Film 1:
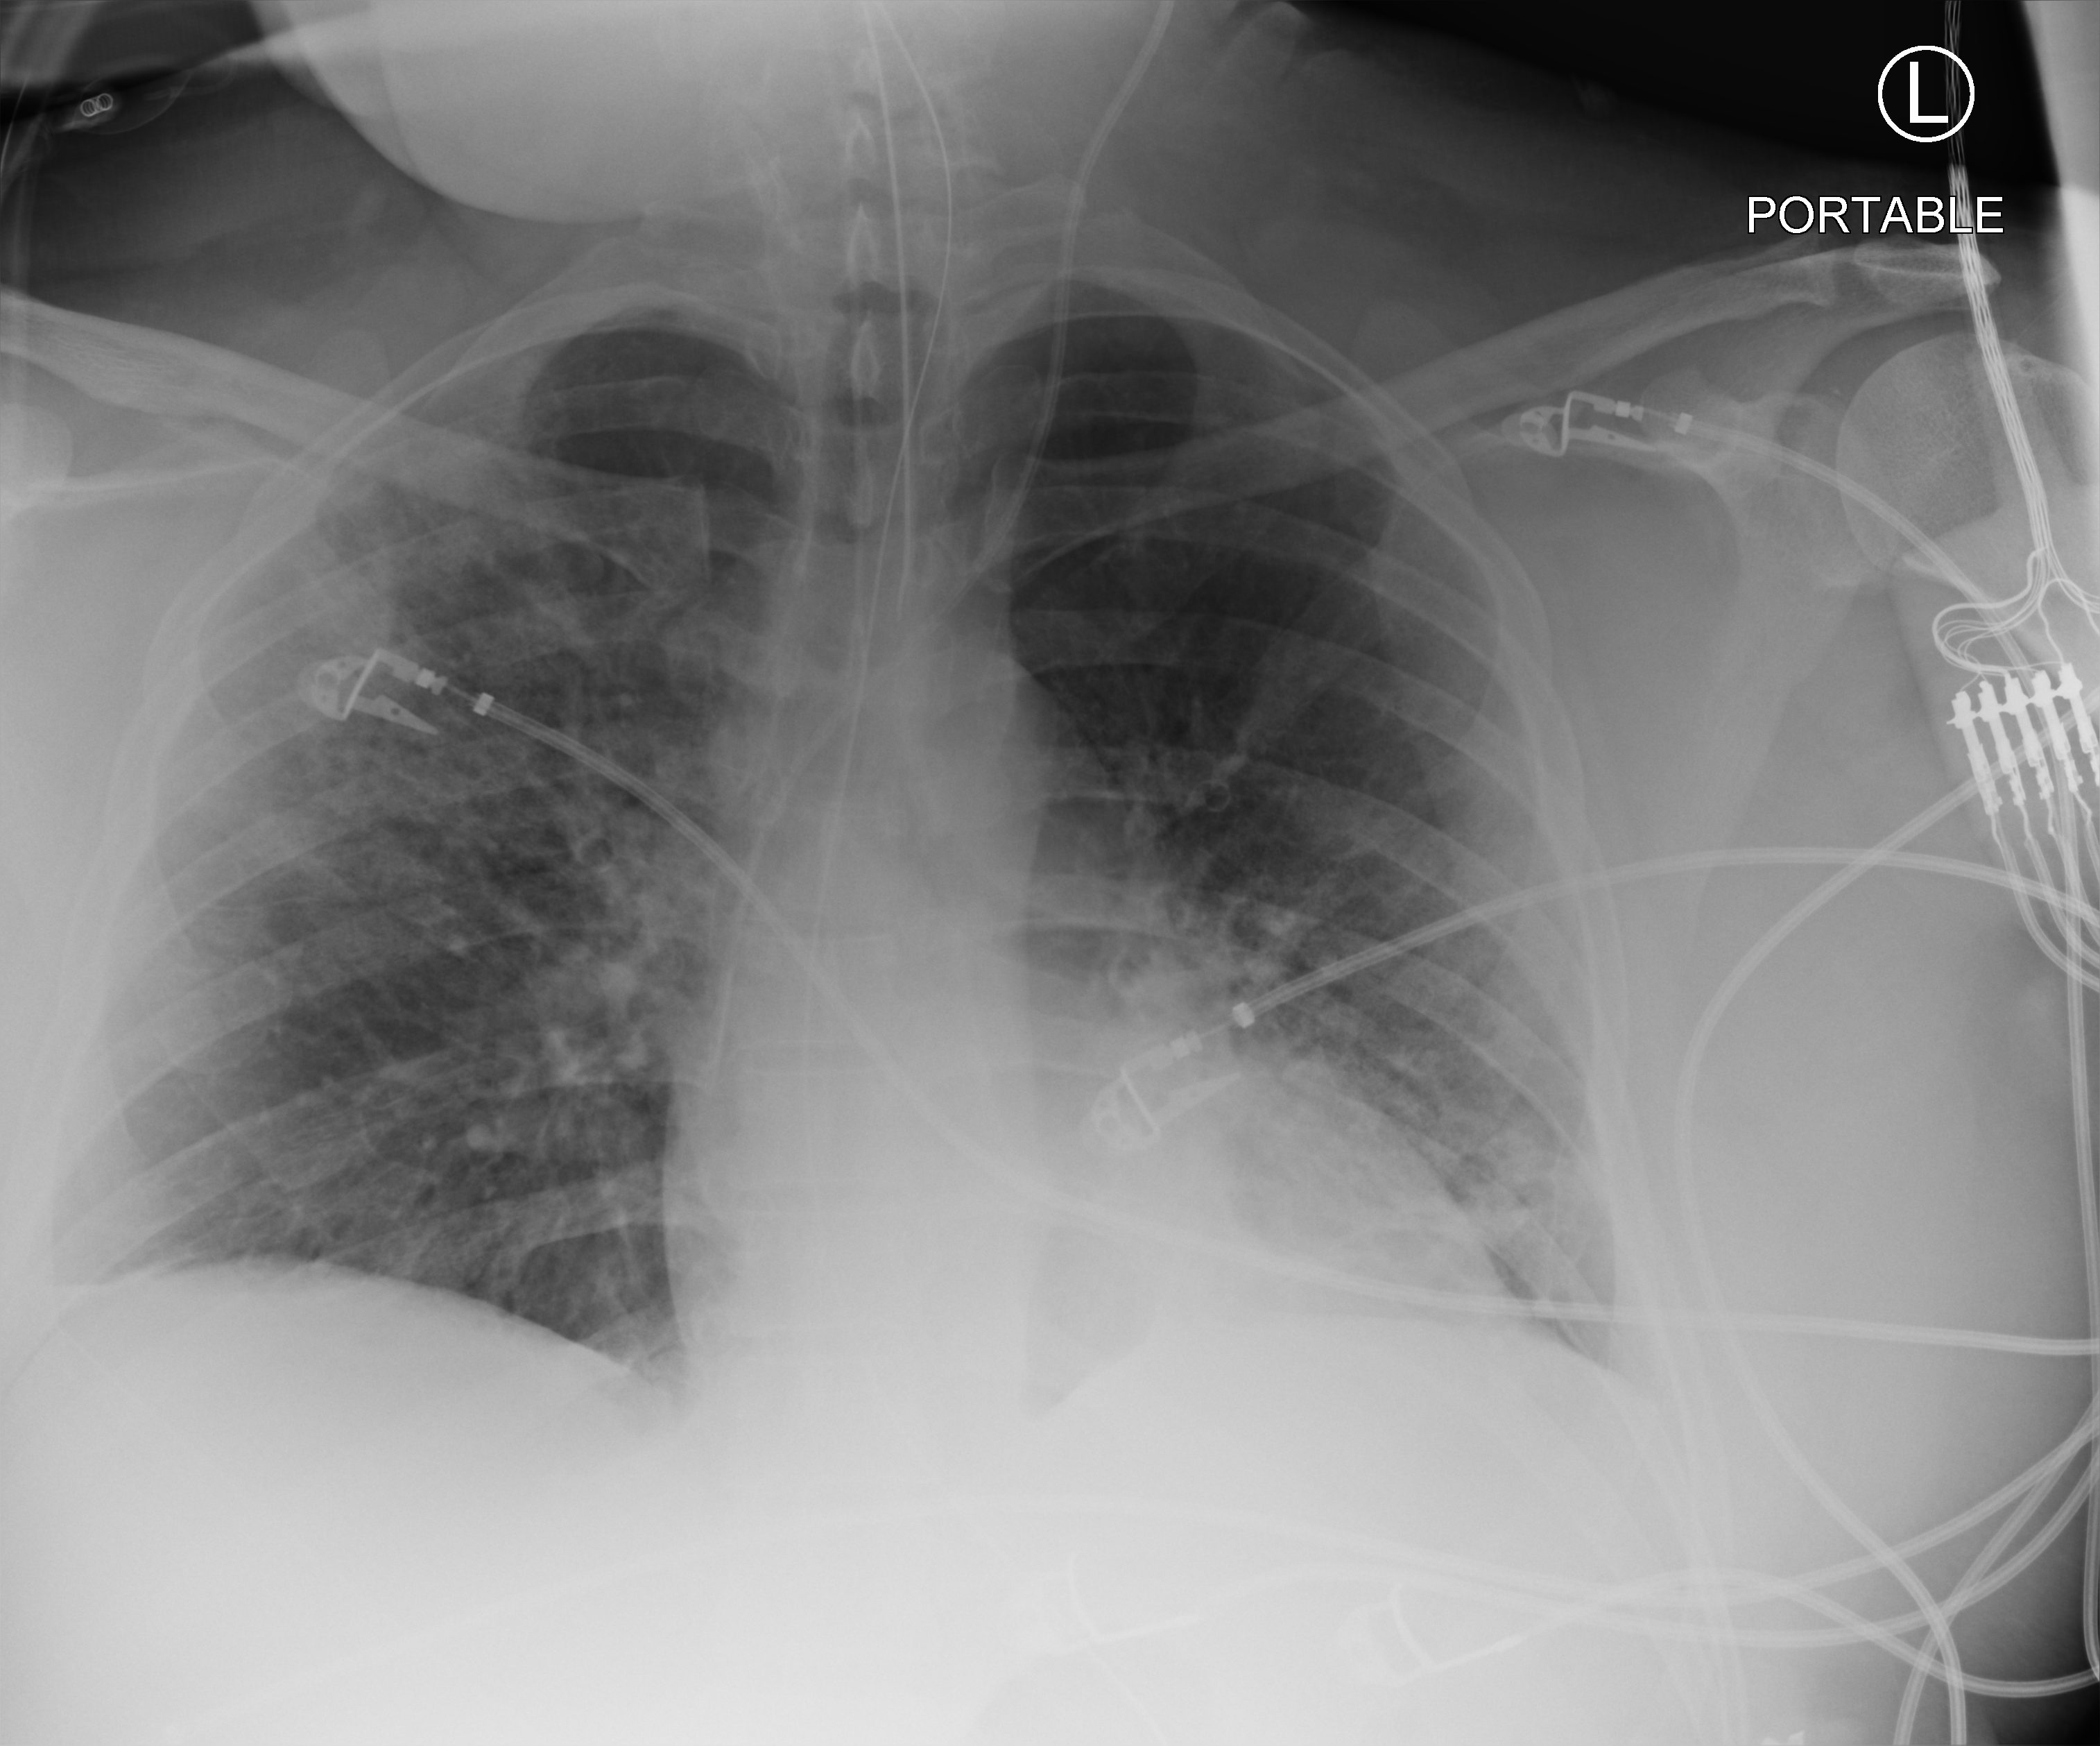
Frontal chest radiograph.
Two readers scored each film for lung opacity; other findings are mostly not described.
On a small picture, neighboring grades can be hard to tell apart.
Right lung: ground-glass opacity, involving up to 50% (readers differ). Left lung: mixed opacity, mostly ground-glass, involving up to 50% (readers differ).
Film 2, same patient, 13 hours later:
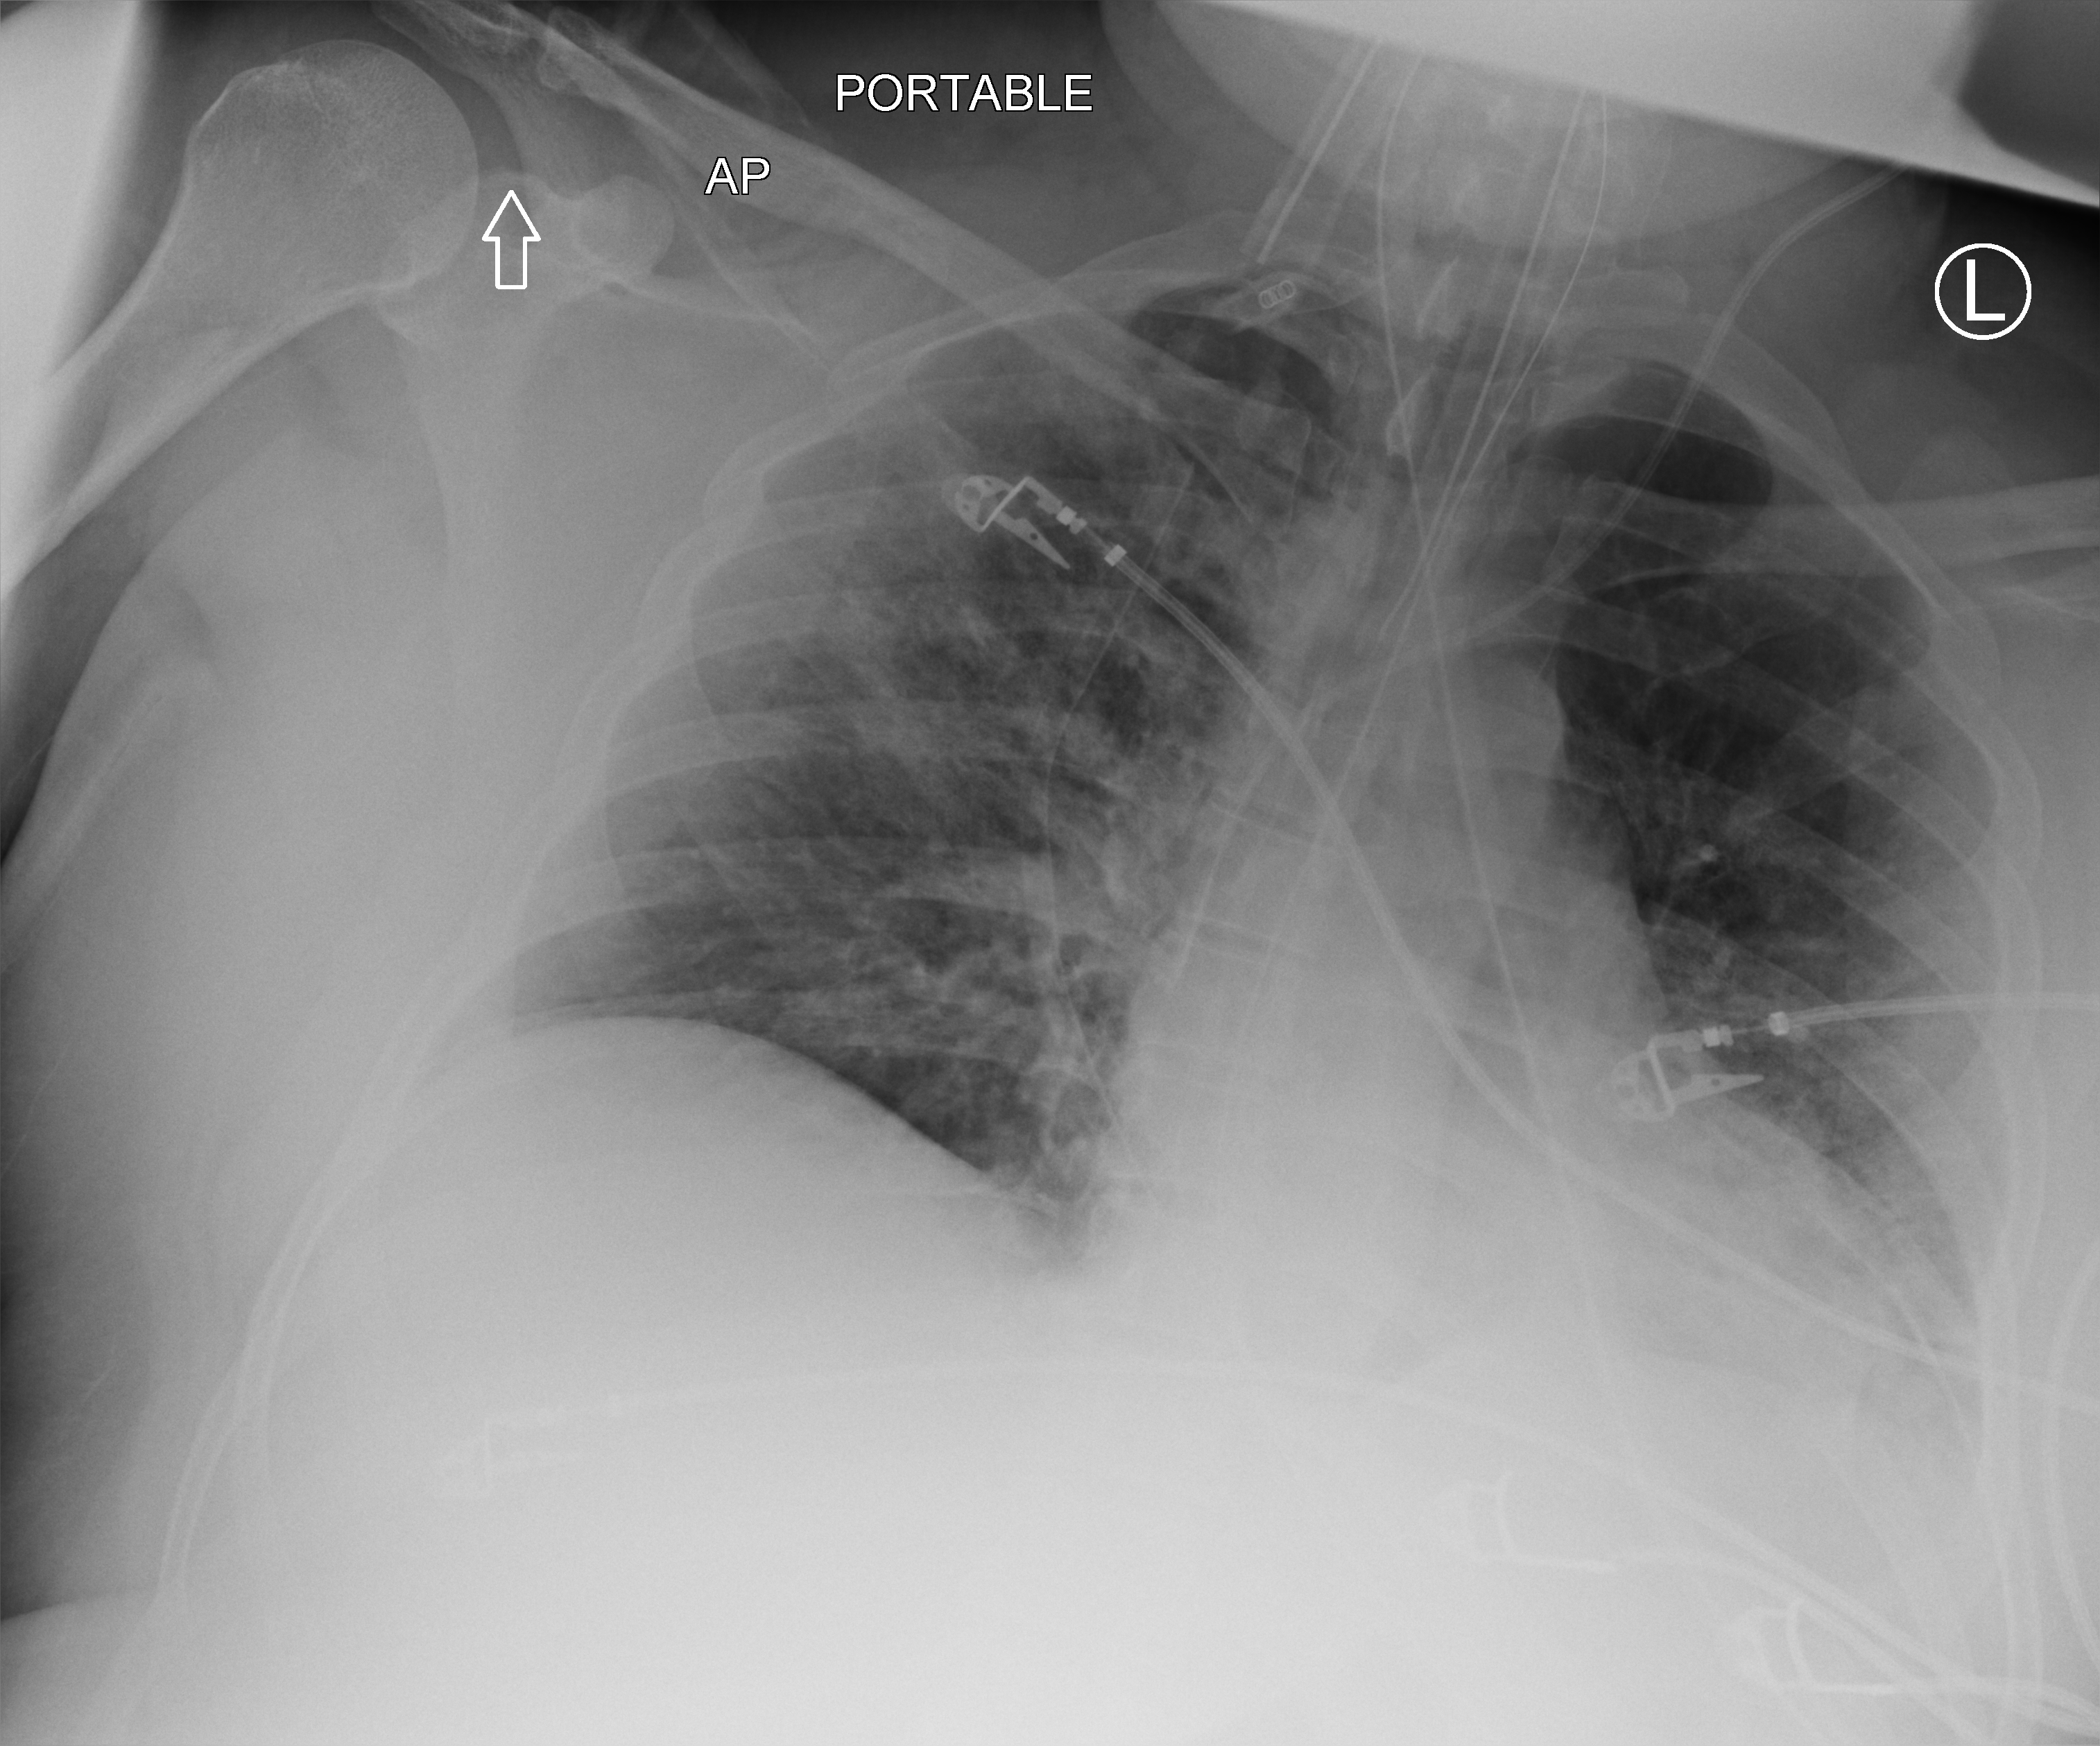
Right lung: ground-glass opacity, involving 25–75% (readers differ). Left lung: one reader saw mixed opacity, mostly ground-glass, involving under 25%; the other saw ground-glass opacity, involving 25–50%.
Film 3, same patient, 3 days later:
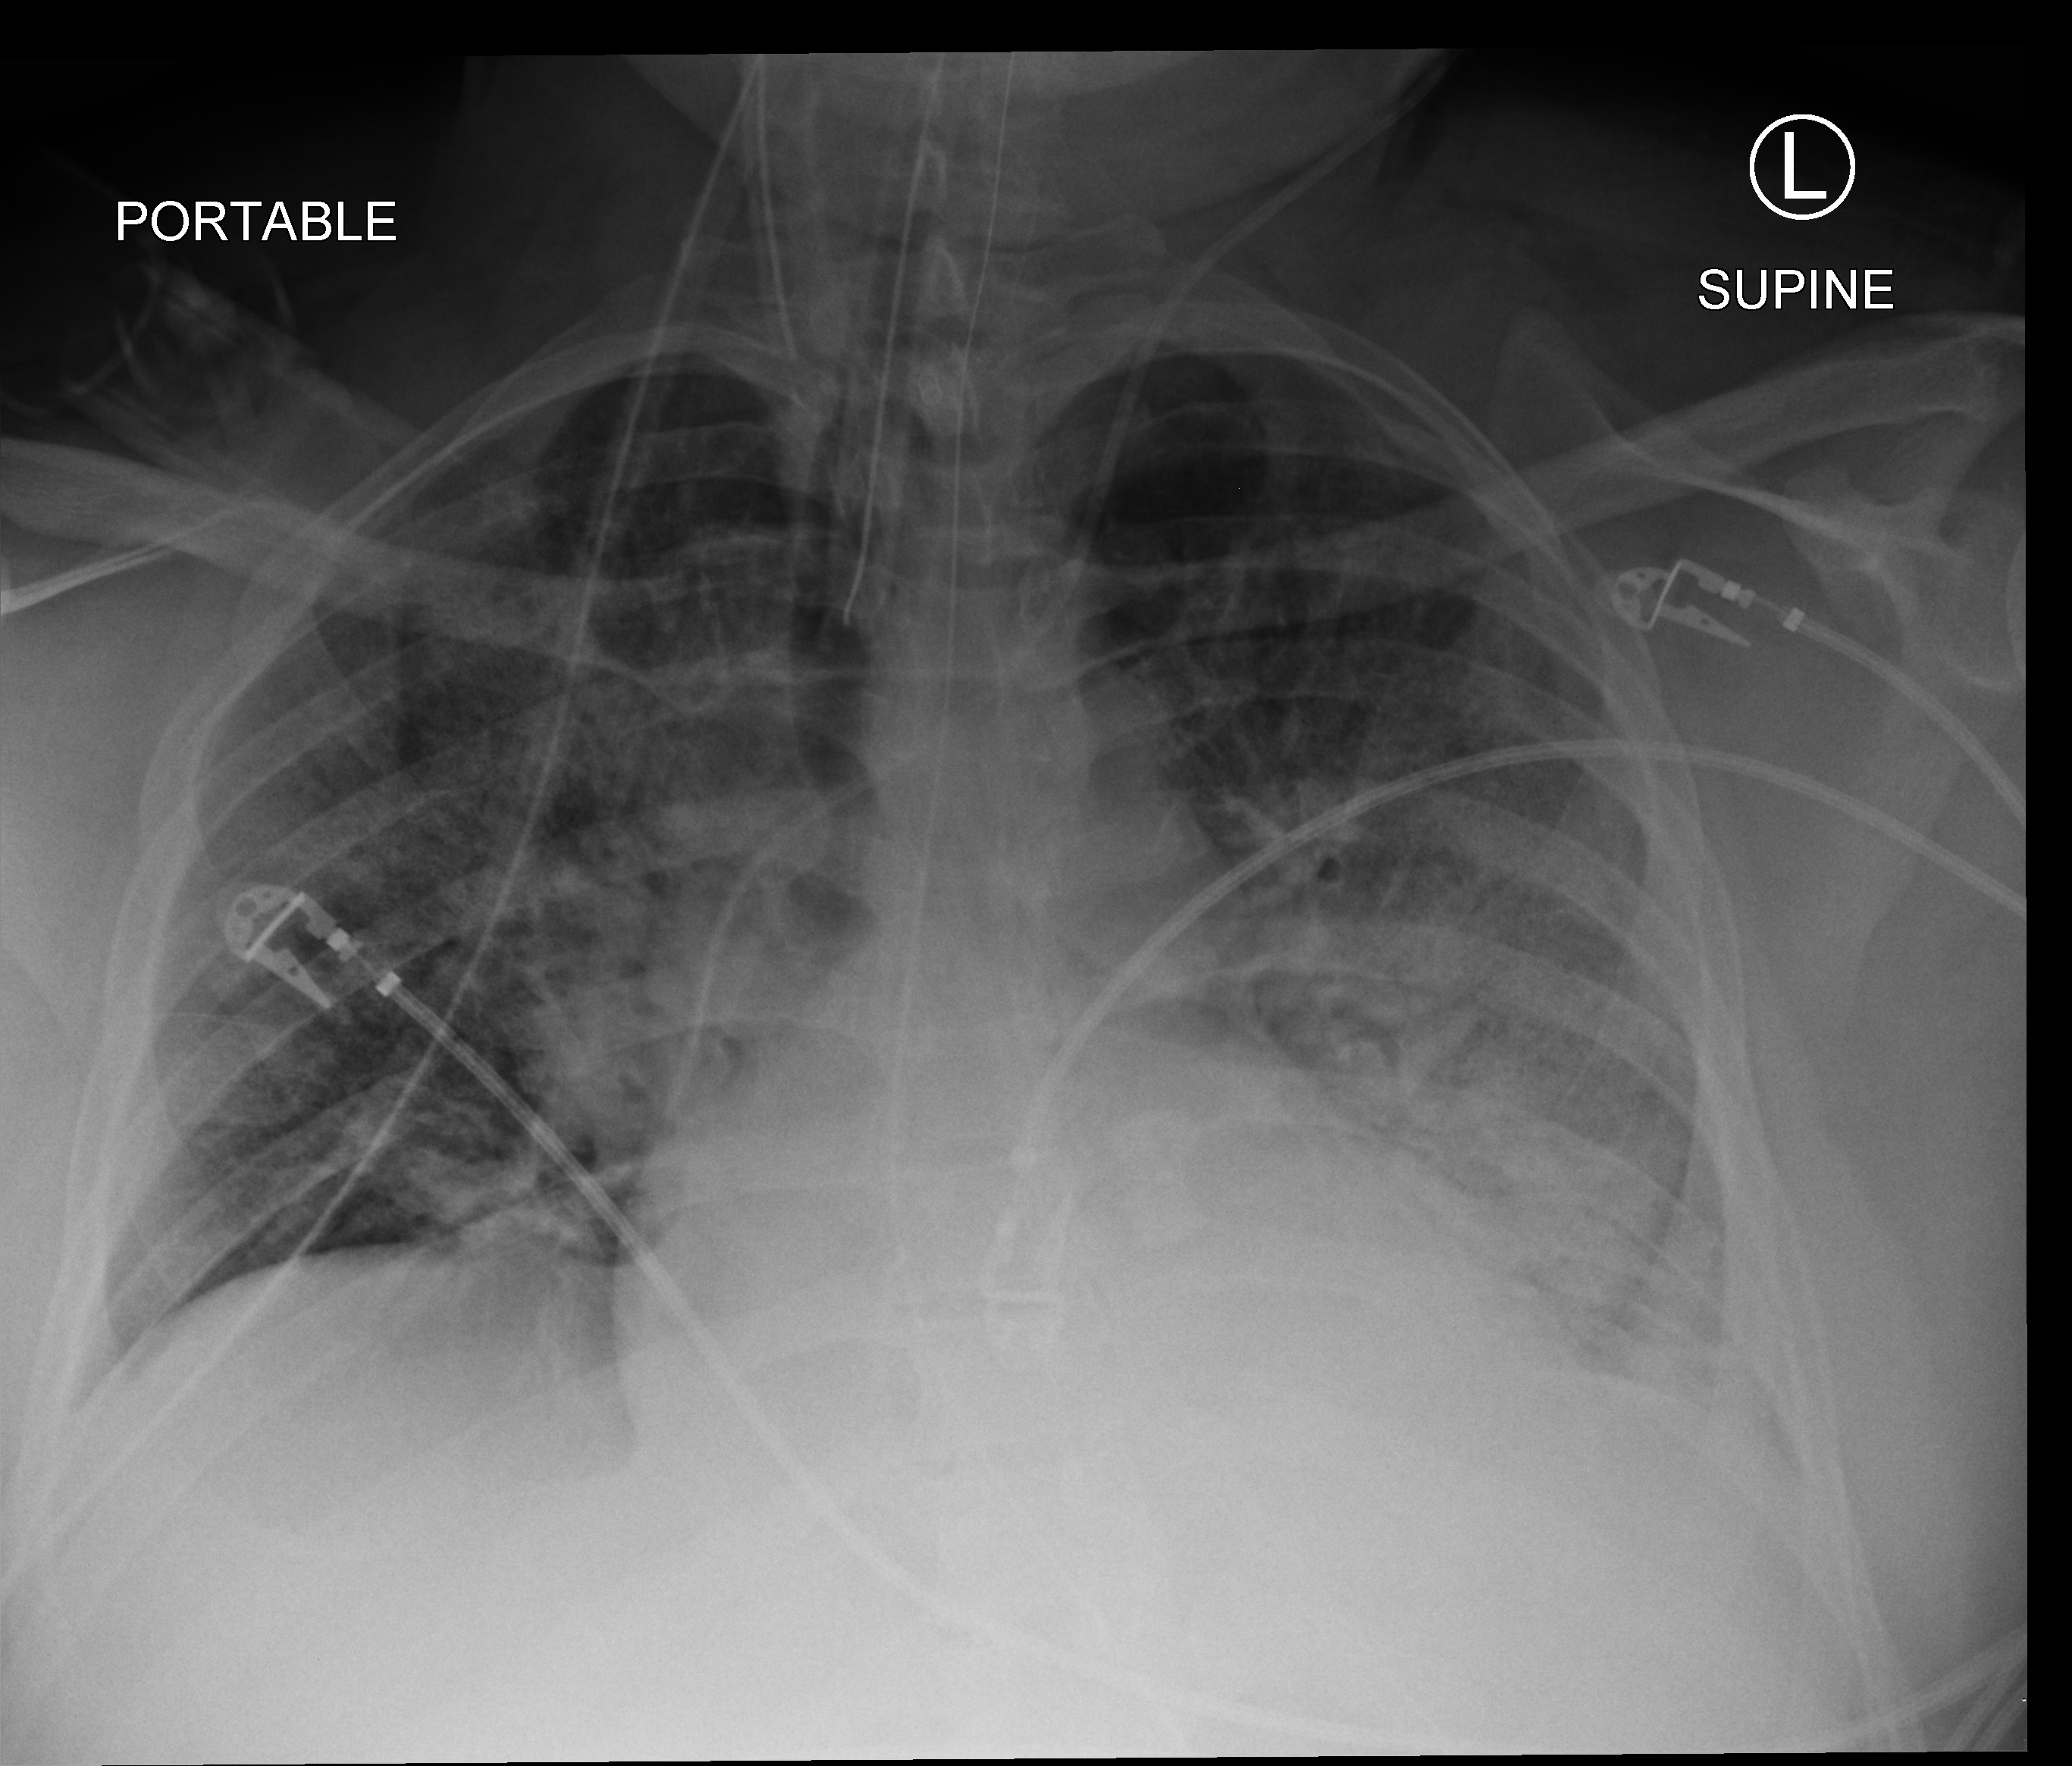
Right lung: ground-glass opacity, involving 51–100% (readers differ). Left lung: mixed opacity, mostly ground-glass, involving 51–75%.
From the first film to the last, mean total extent rose from 3 to 6.5 of 8.